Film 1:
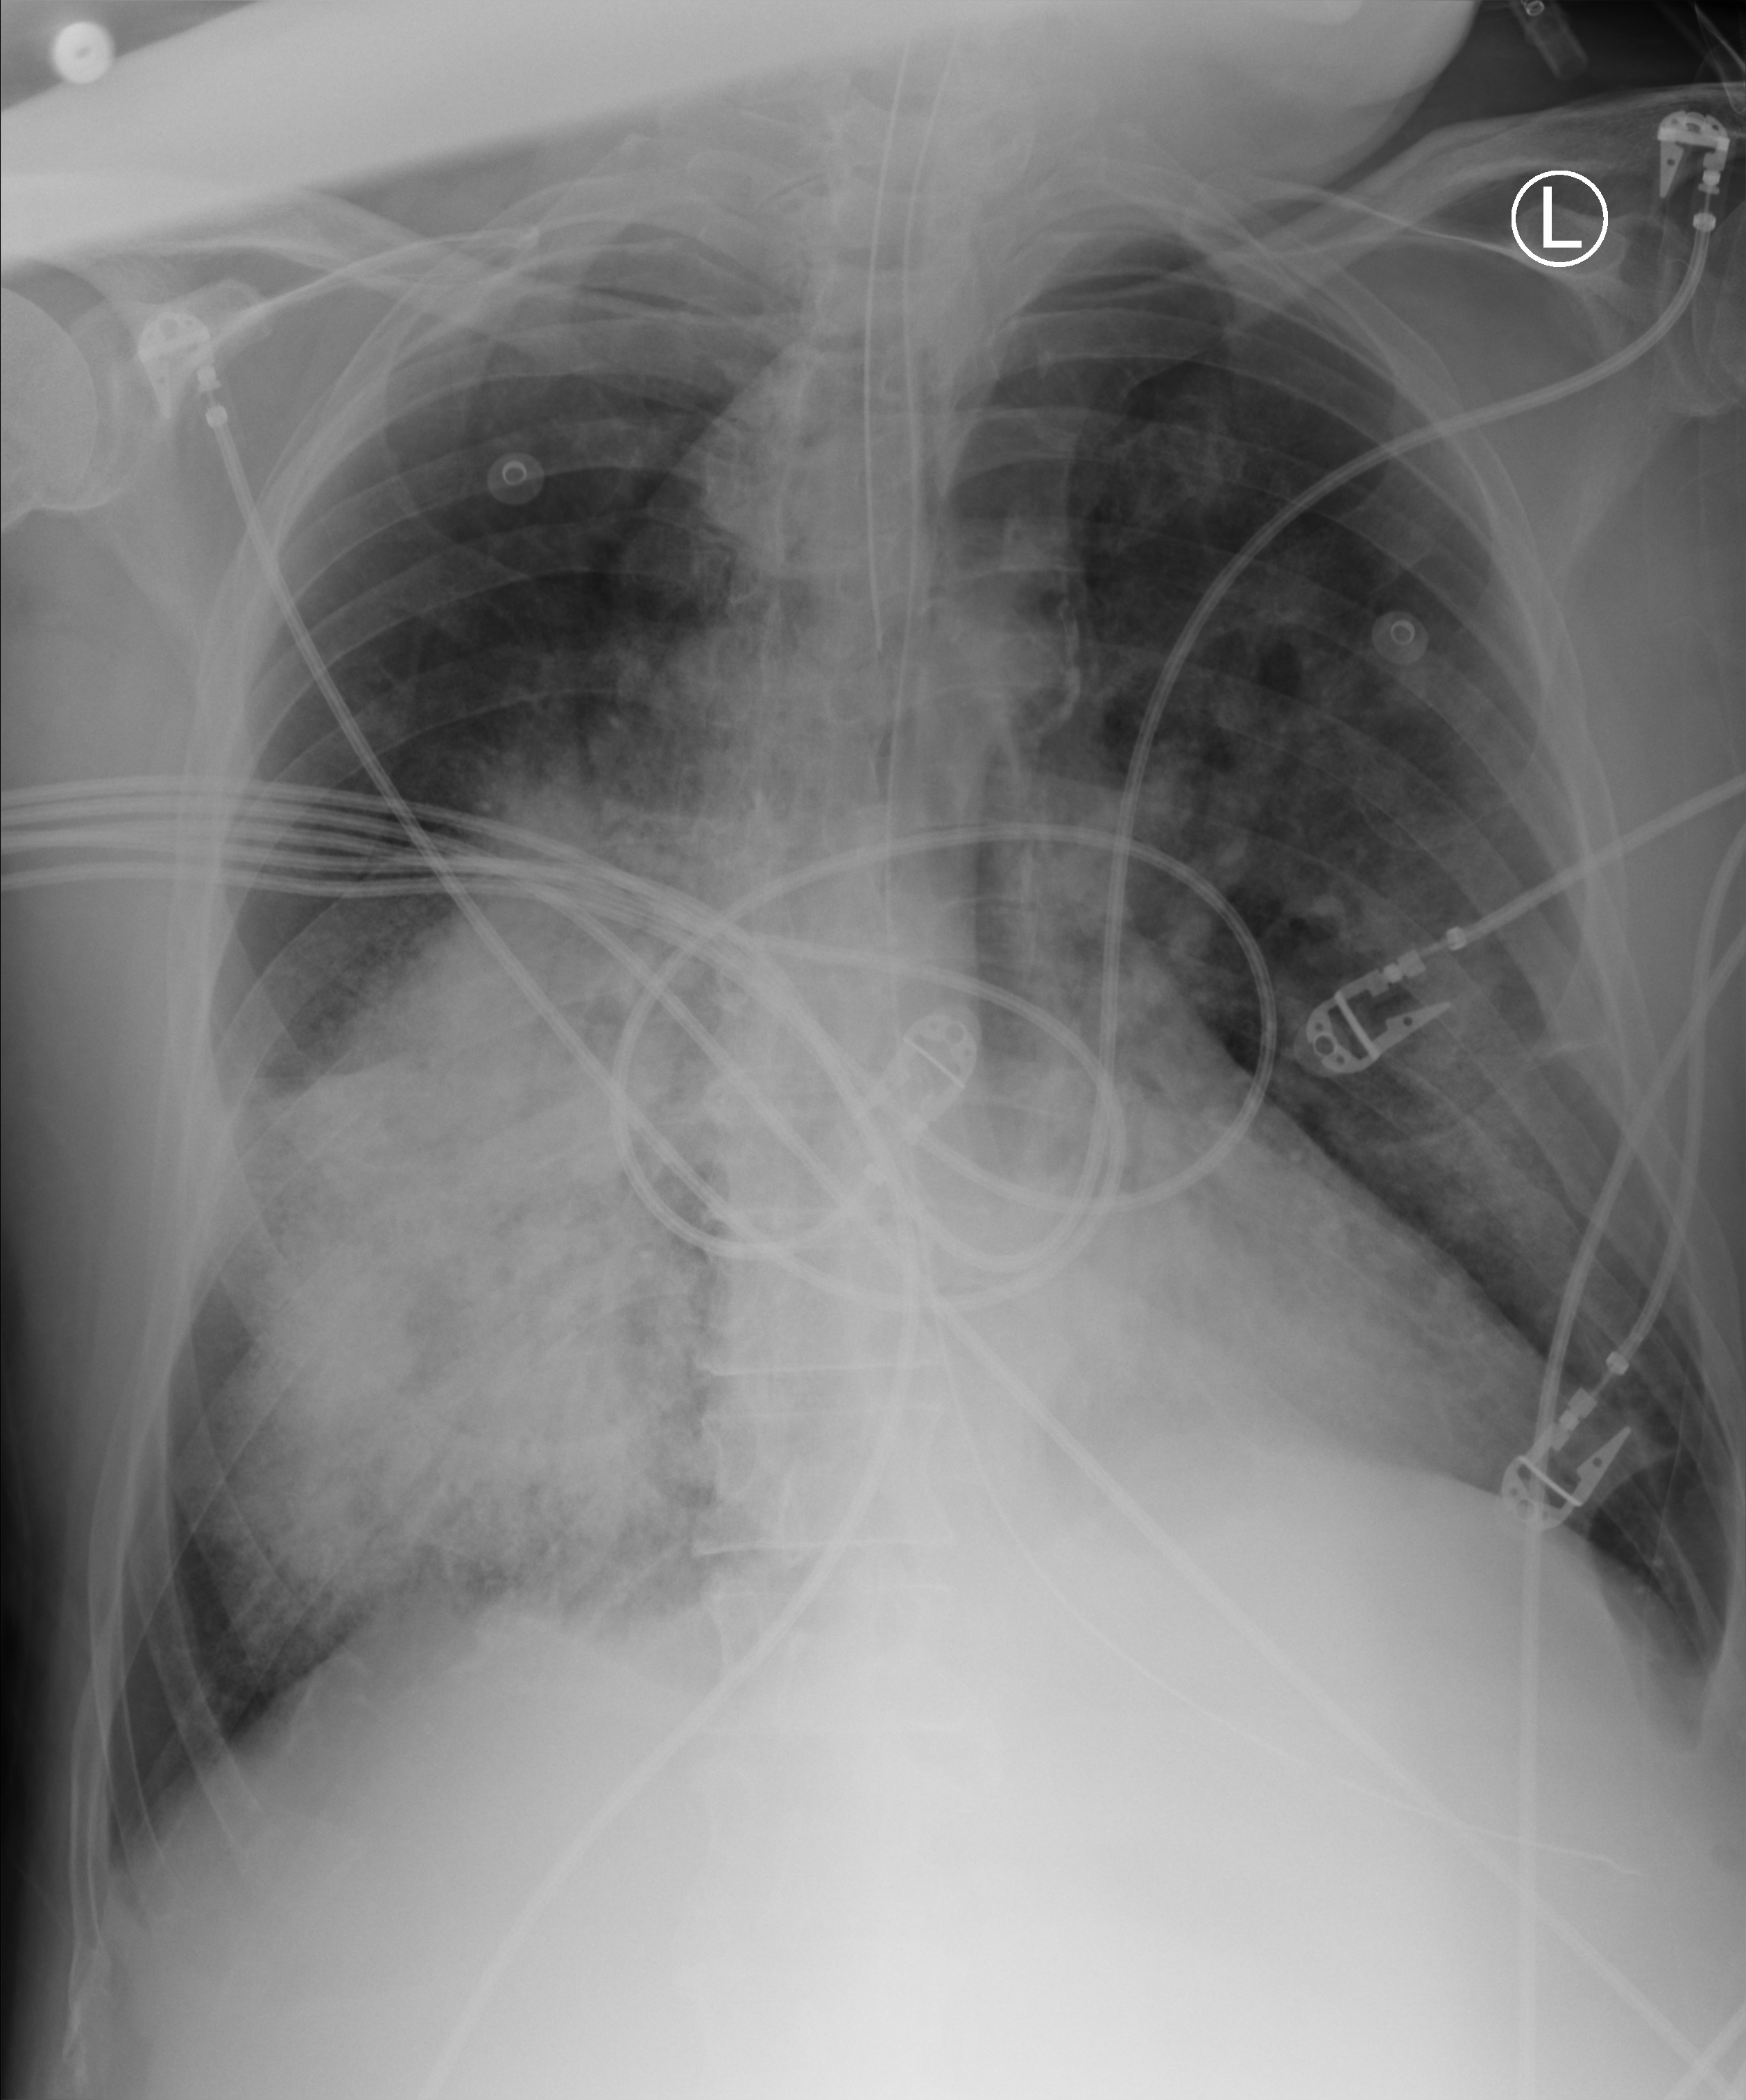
Frontal chest film.
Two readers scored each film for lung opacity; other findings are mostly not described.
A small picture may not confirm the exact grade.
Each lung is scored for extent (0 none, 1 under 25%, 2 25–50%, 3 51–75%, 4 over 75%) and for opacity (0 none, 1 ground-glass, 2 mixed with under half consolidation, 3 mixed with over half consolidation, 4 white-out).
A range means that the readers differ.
Right lung extent 3, opacity 3; left lung extent 2–3, opacity 1. Mean totals: extent 5.5 of 8, opacity 4 of 8.
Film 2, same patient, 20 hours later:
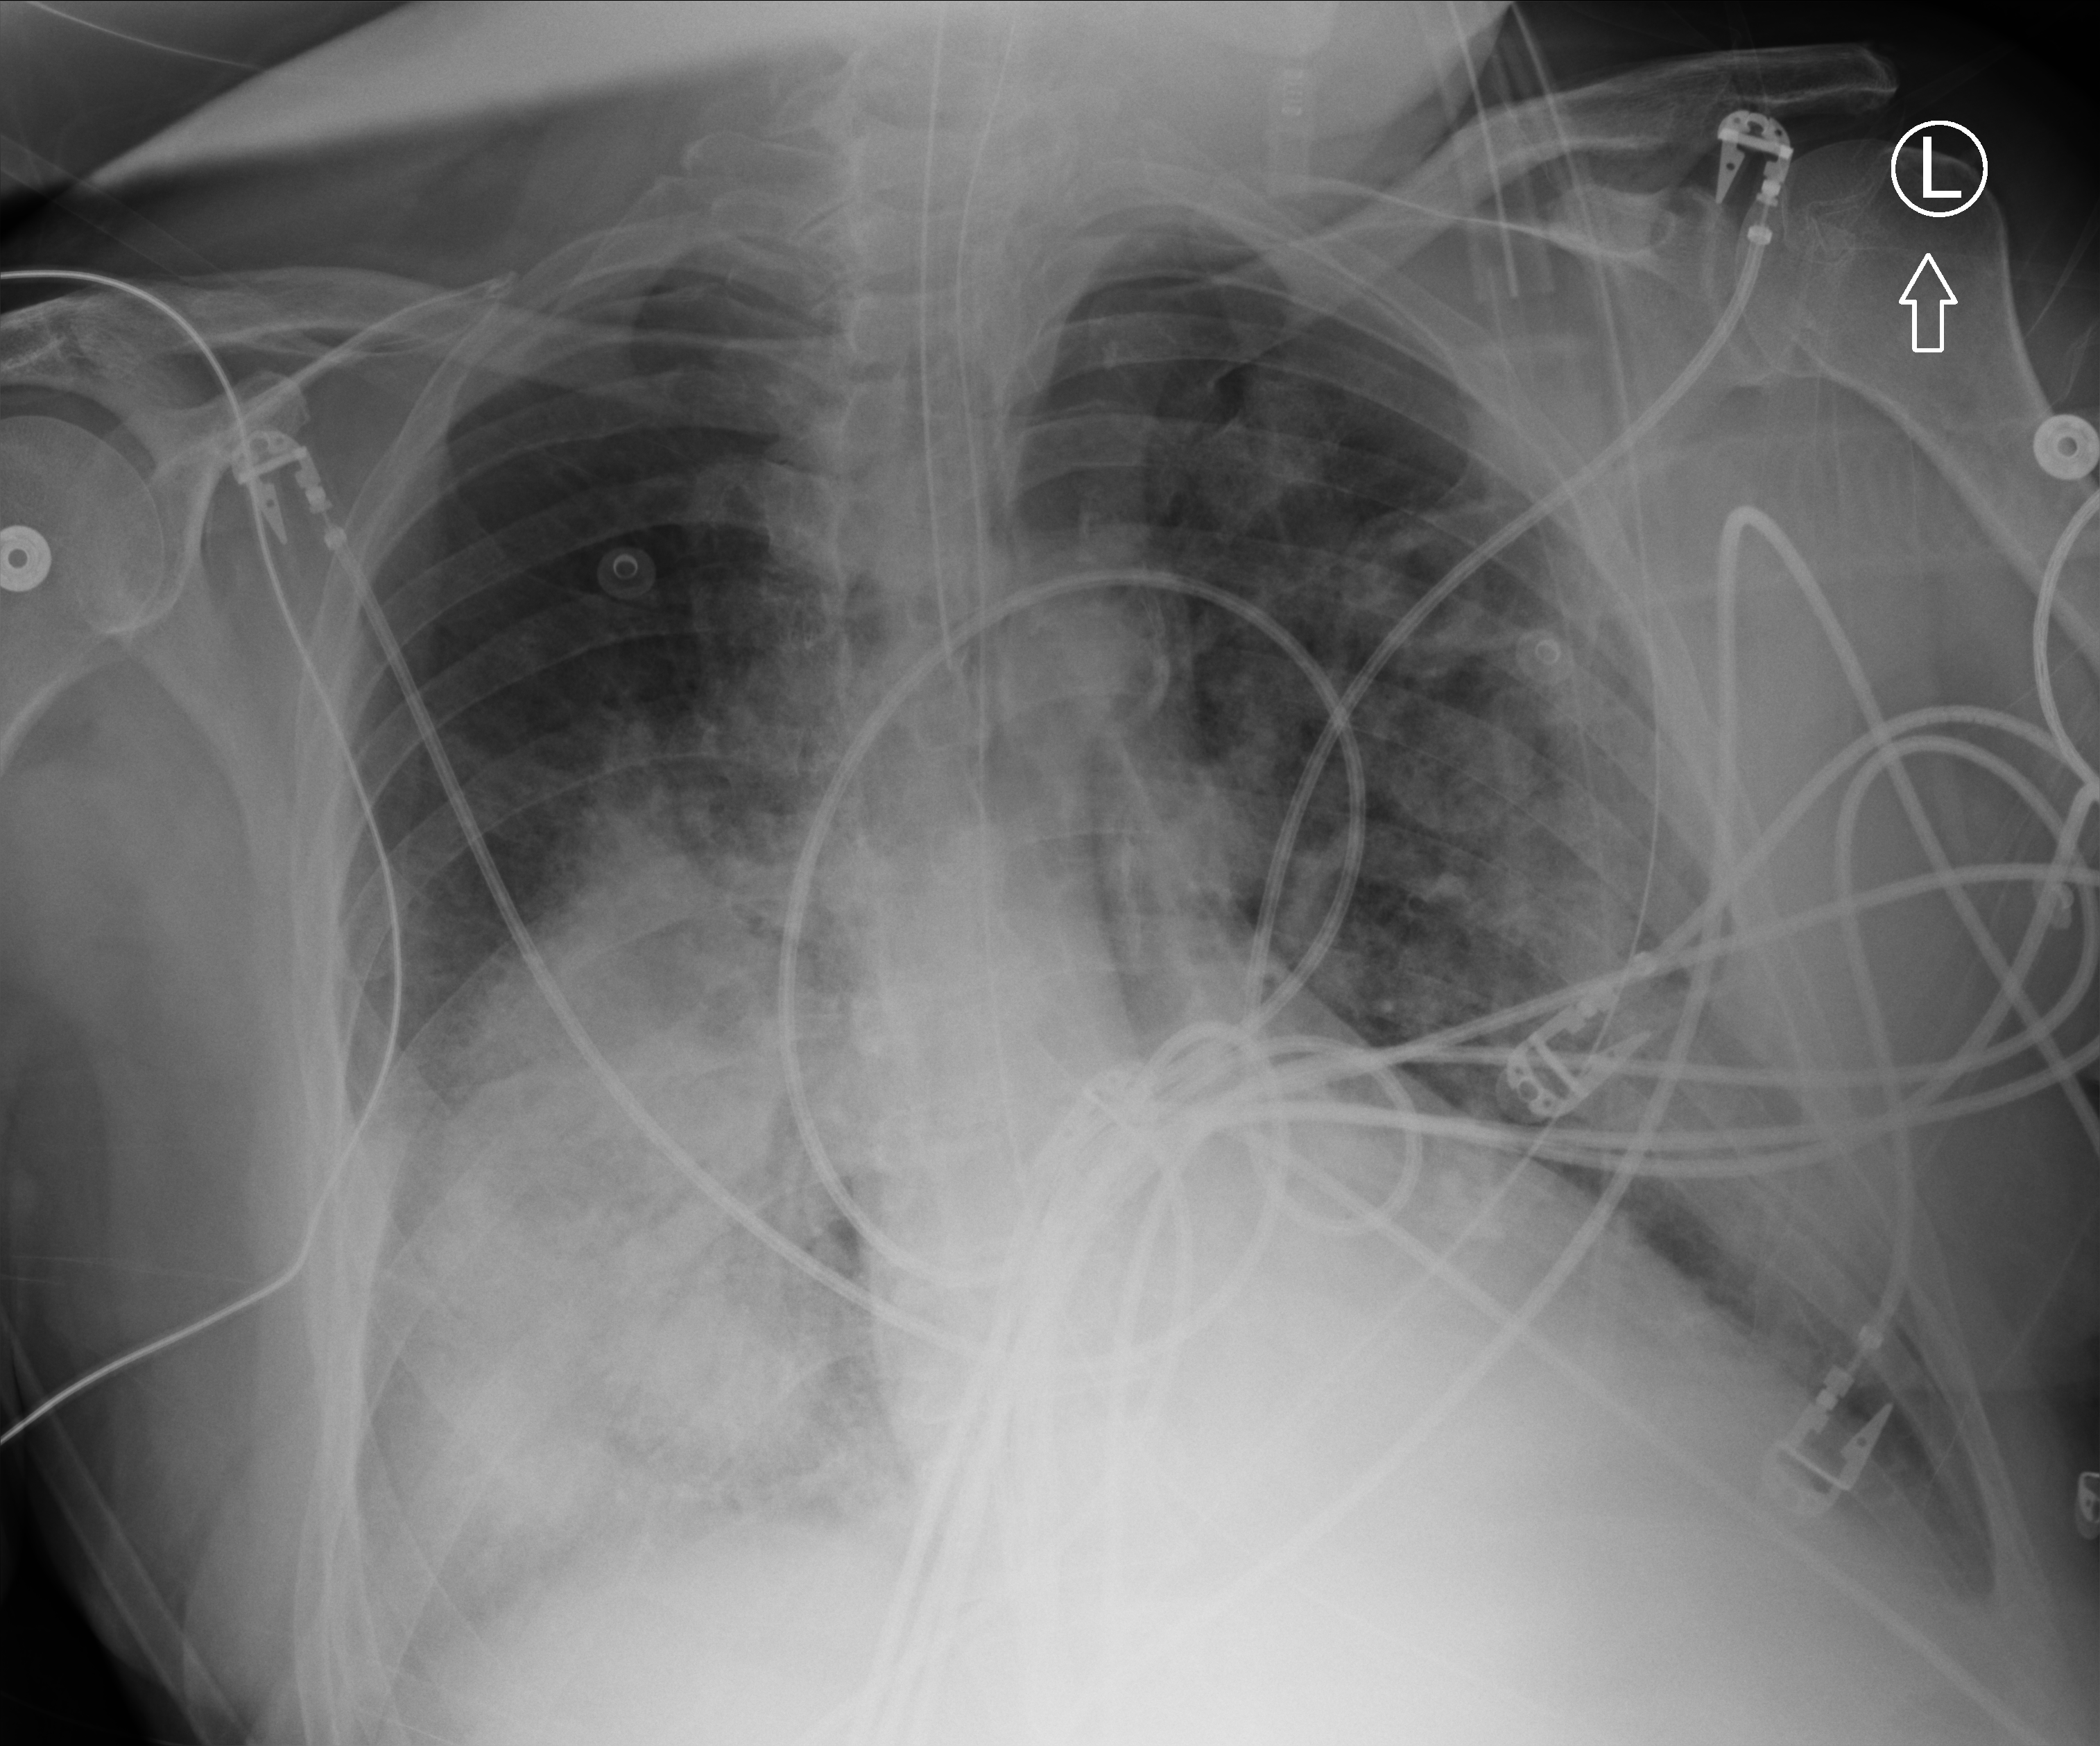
Right lung extent 3, opacity 3; left lung extent 3, opacity 1–2. Mean totals: extent 6 of 8, opacity 4.5 of 8.
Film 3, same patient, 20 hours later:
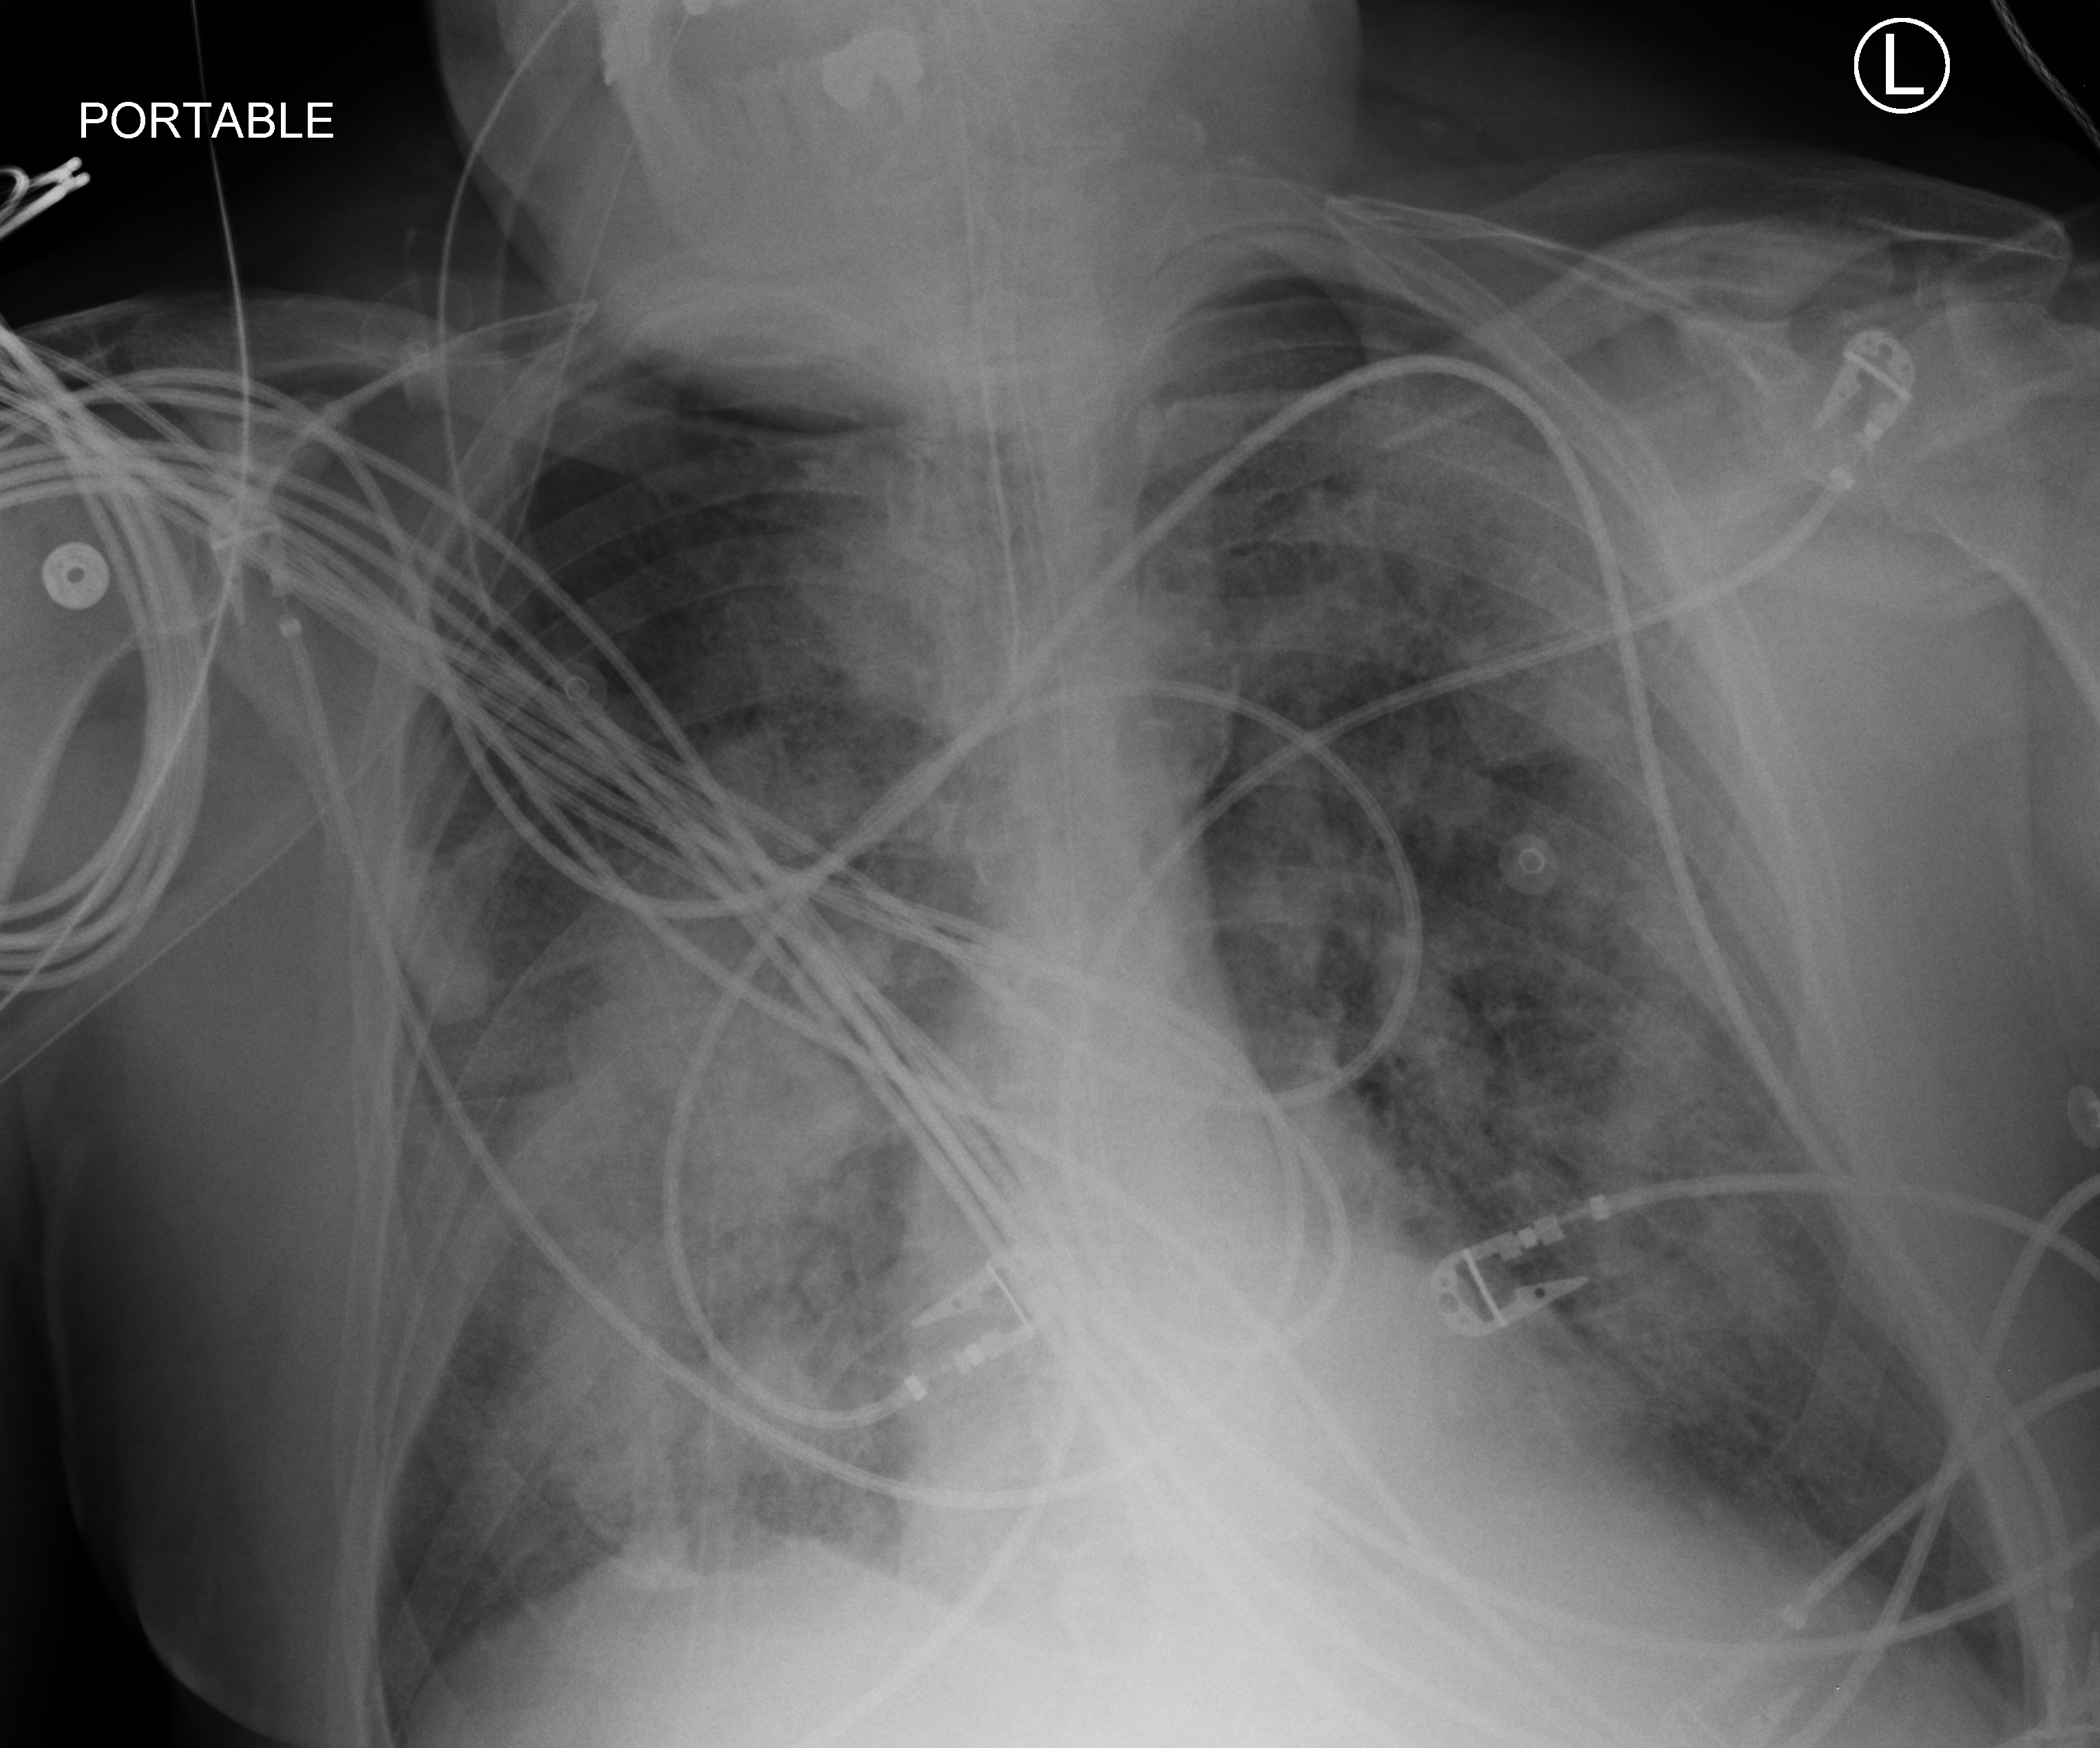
Right lung extent 3, opacity 3; left lung extent 4, opacity 2. Mean totals: extent 7 of 8, opacity 5 of 8.
Mean total extent rose from 5.5 of 8 on the first film to 7 on the last.